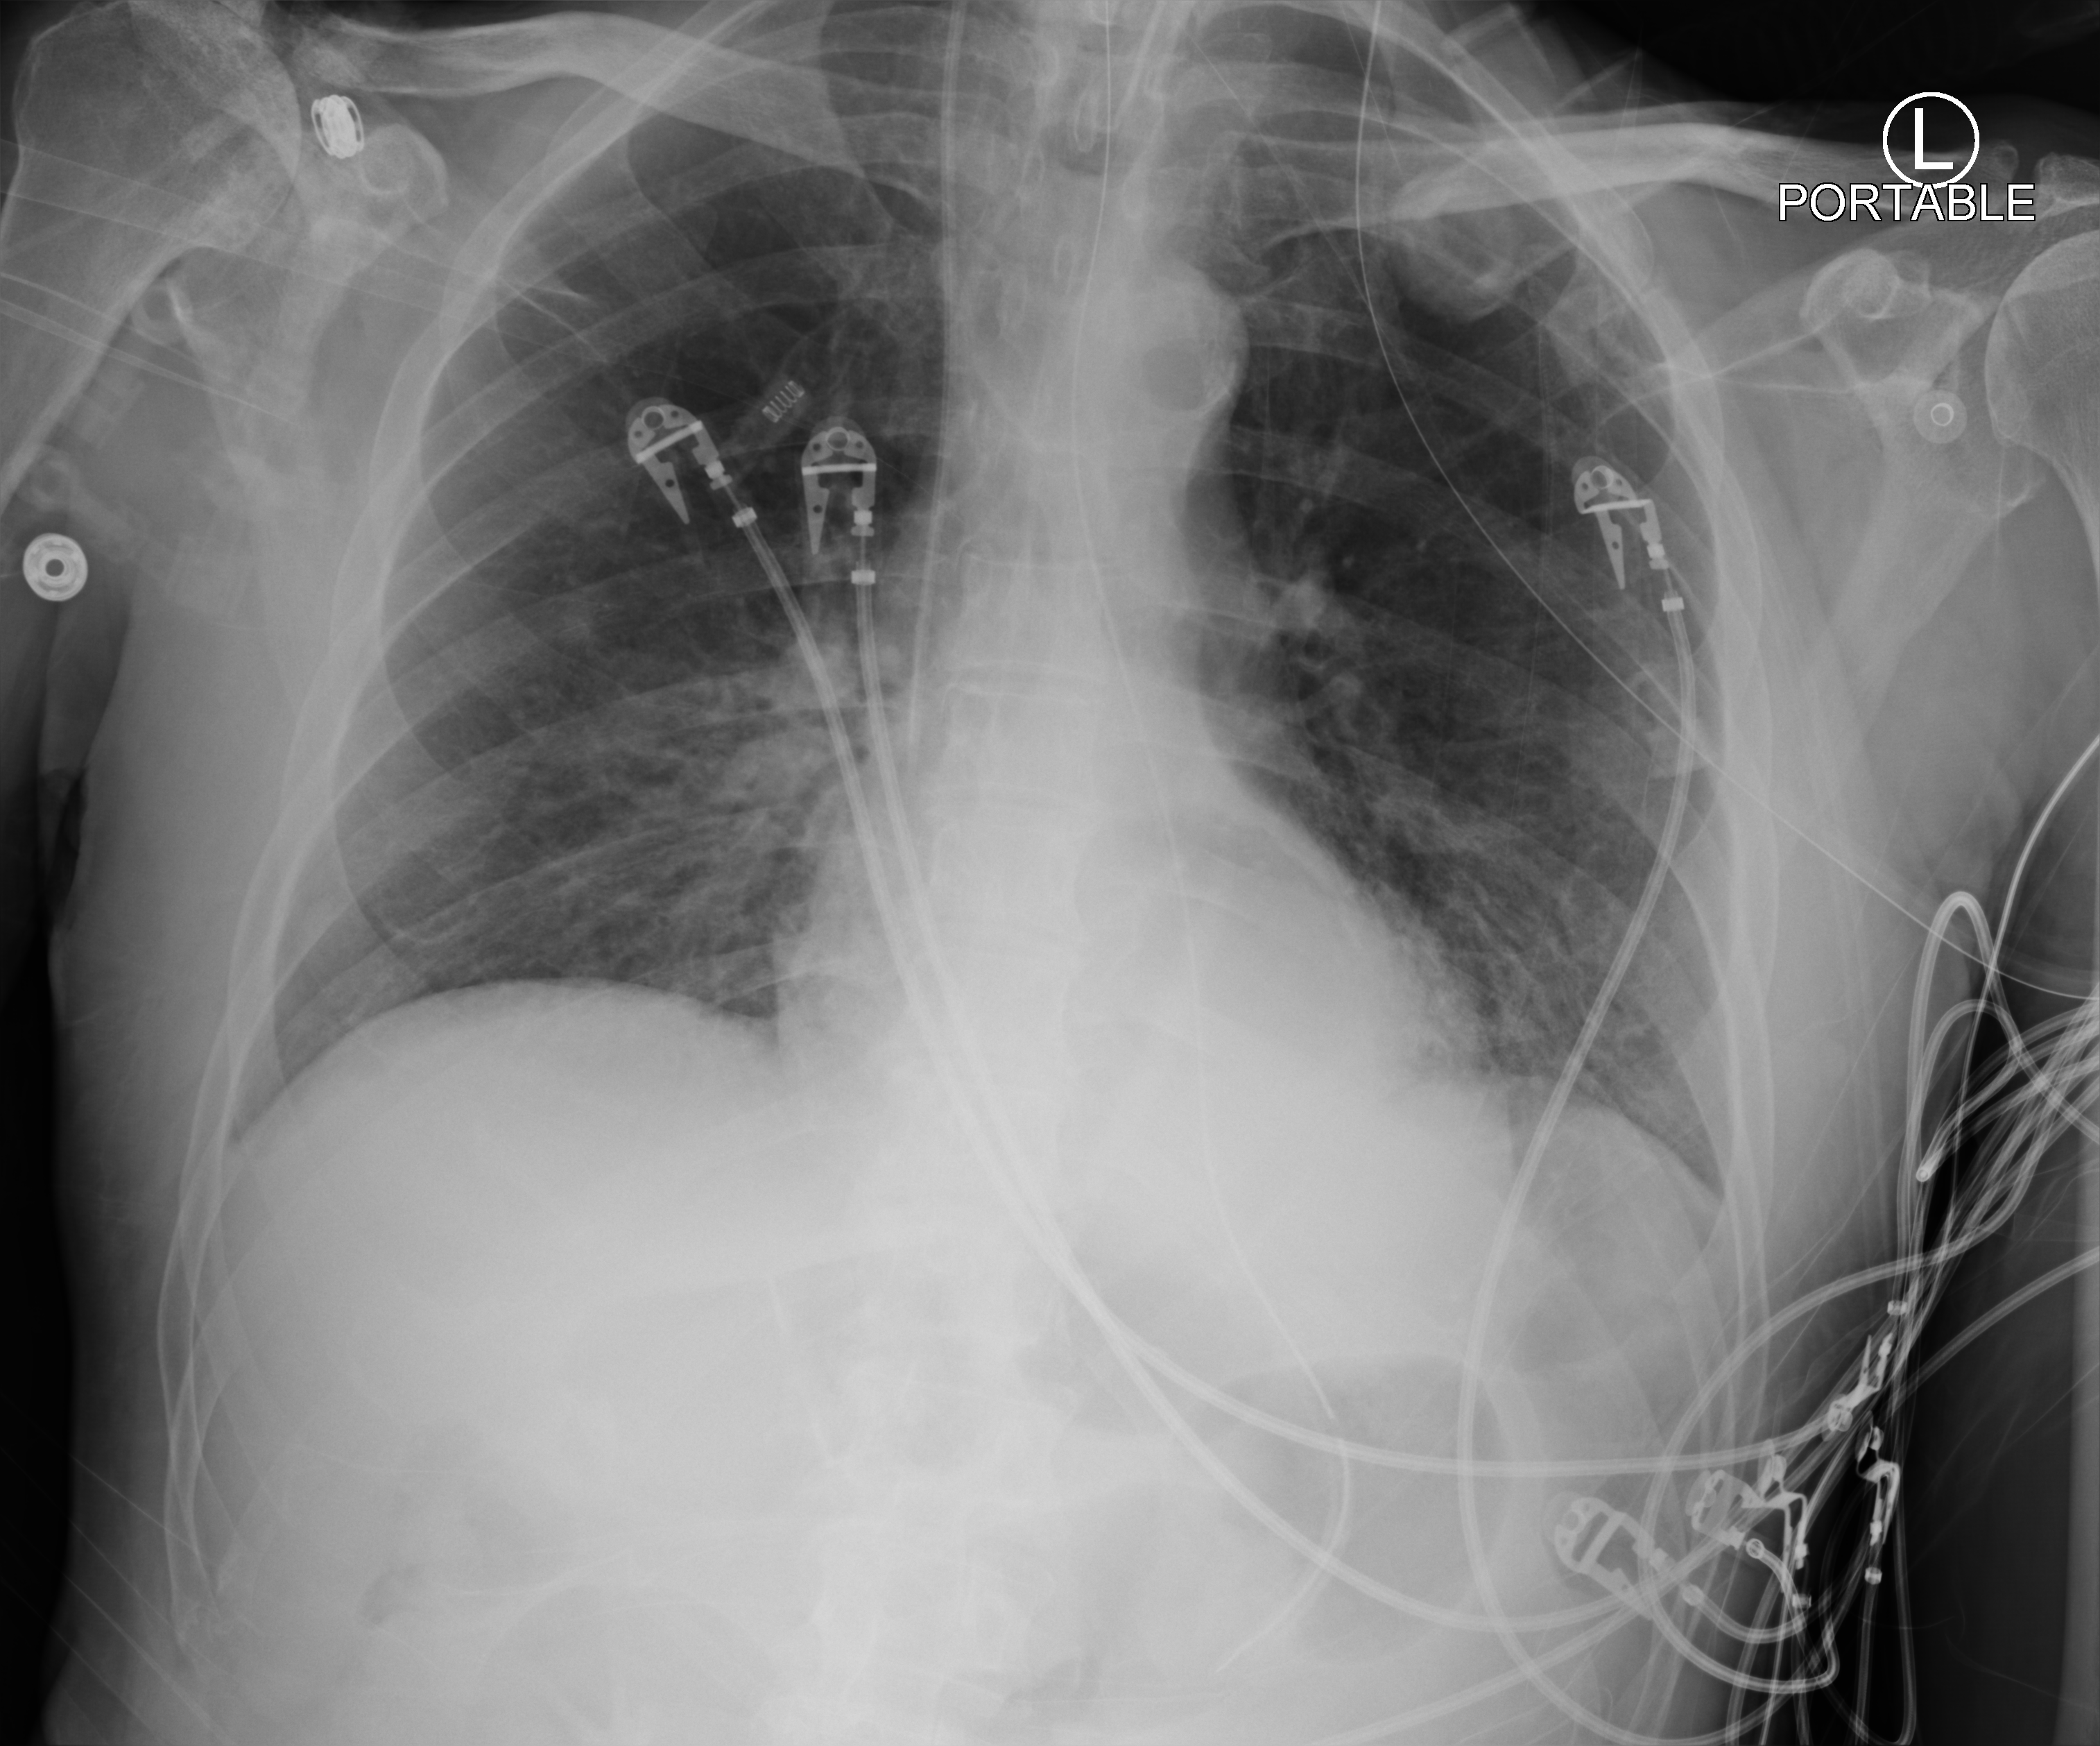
Frontal chest film.
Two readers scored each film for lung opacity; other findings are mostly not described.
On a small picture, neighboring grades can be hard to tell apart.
Right lung: mixed opacity, mostly ground-glass, involving 25–50%. Left lung: mixed opacity, mostly ground-glass, involving under 25%.